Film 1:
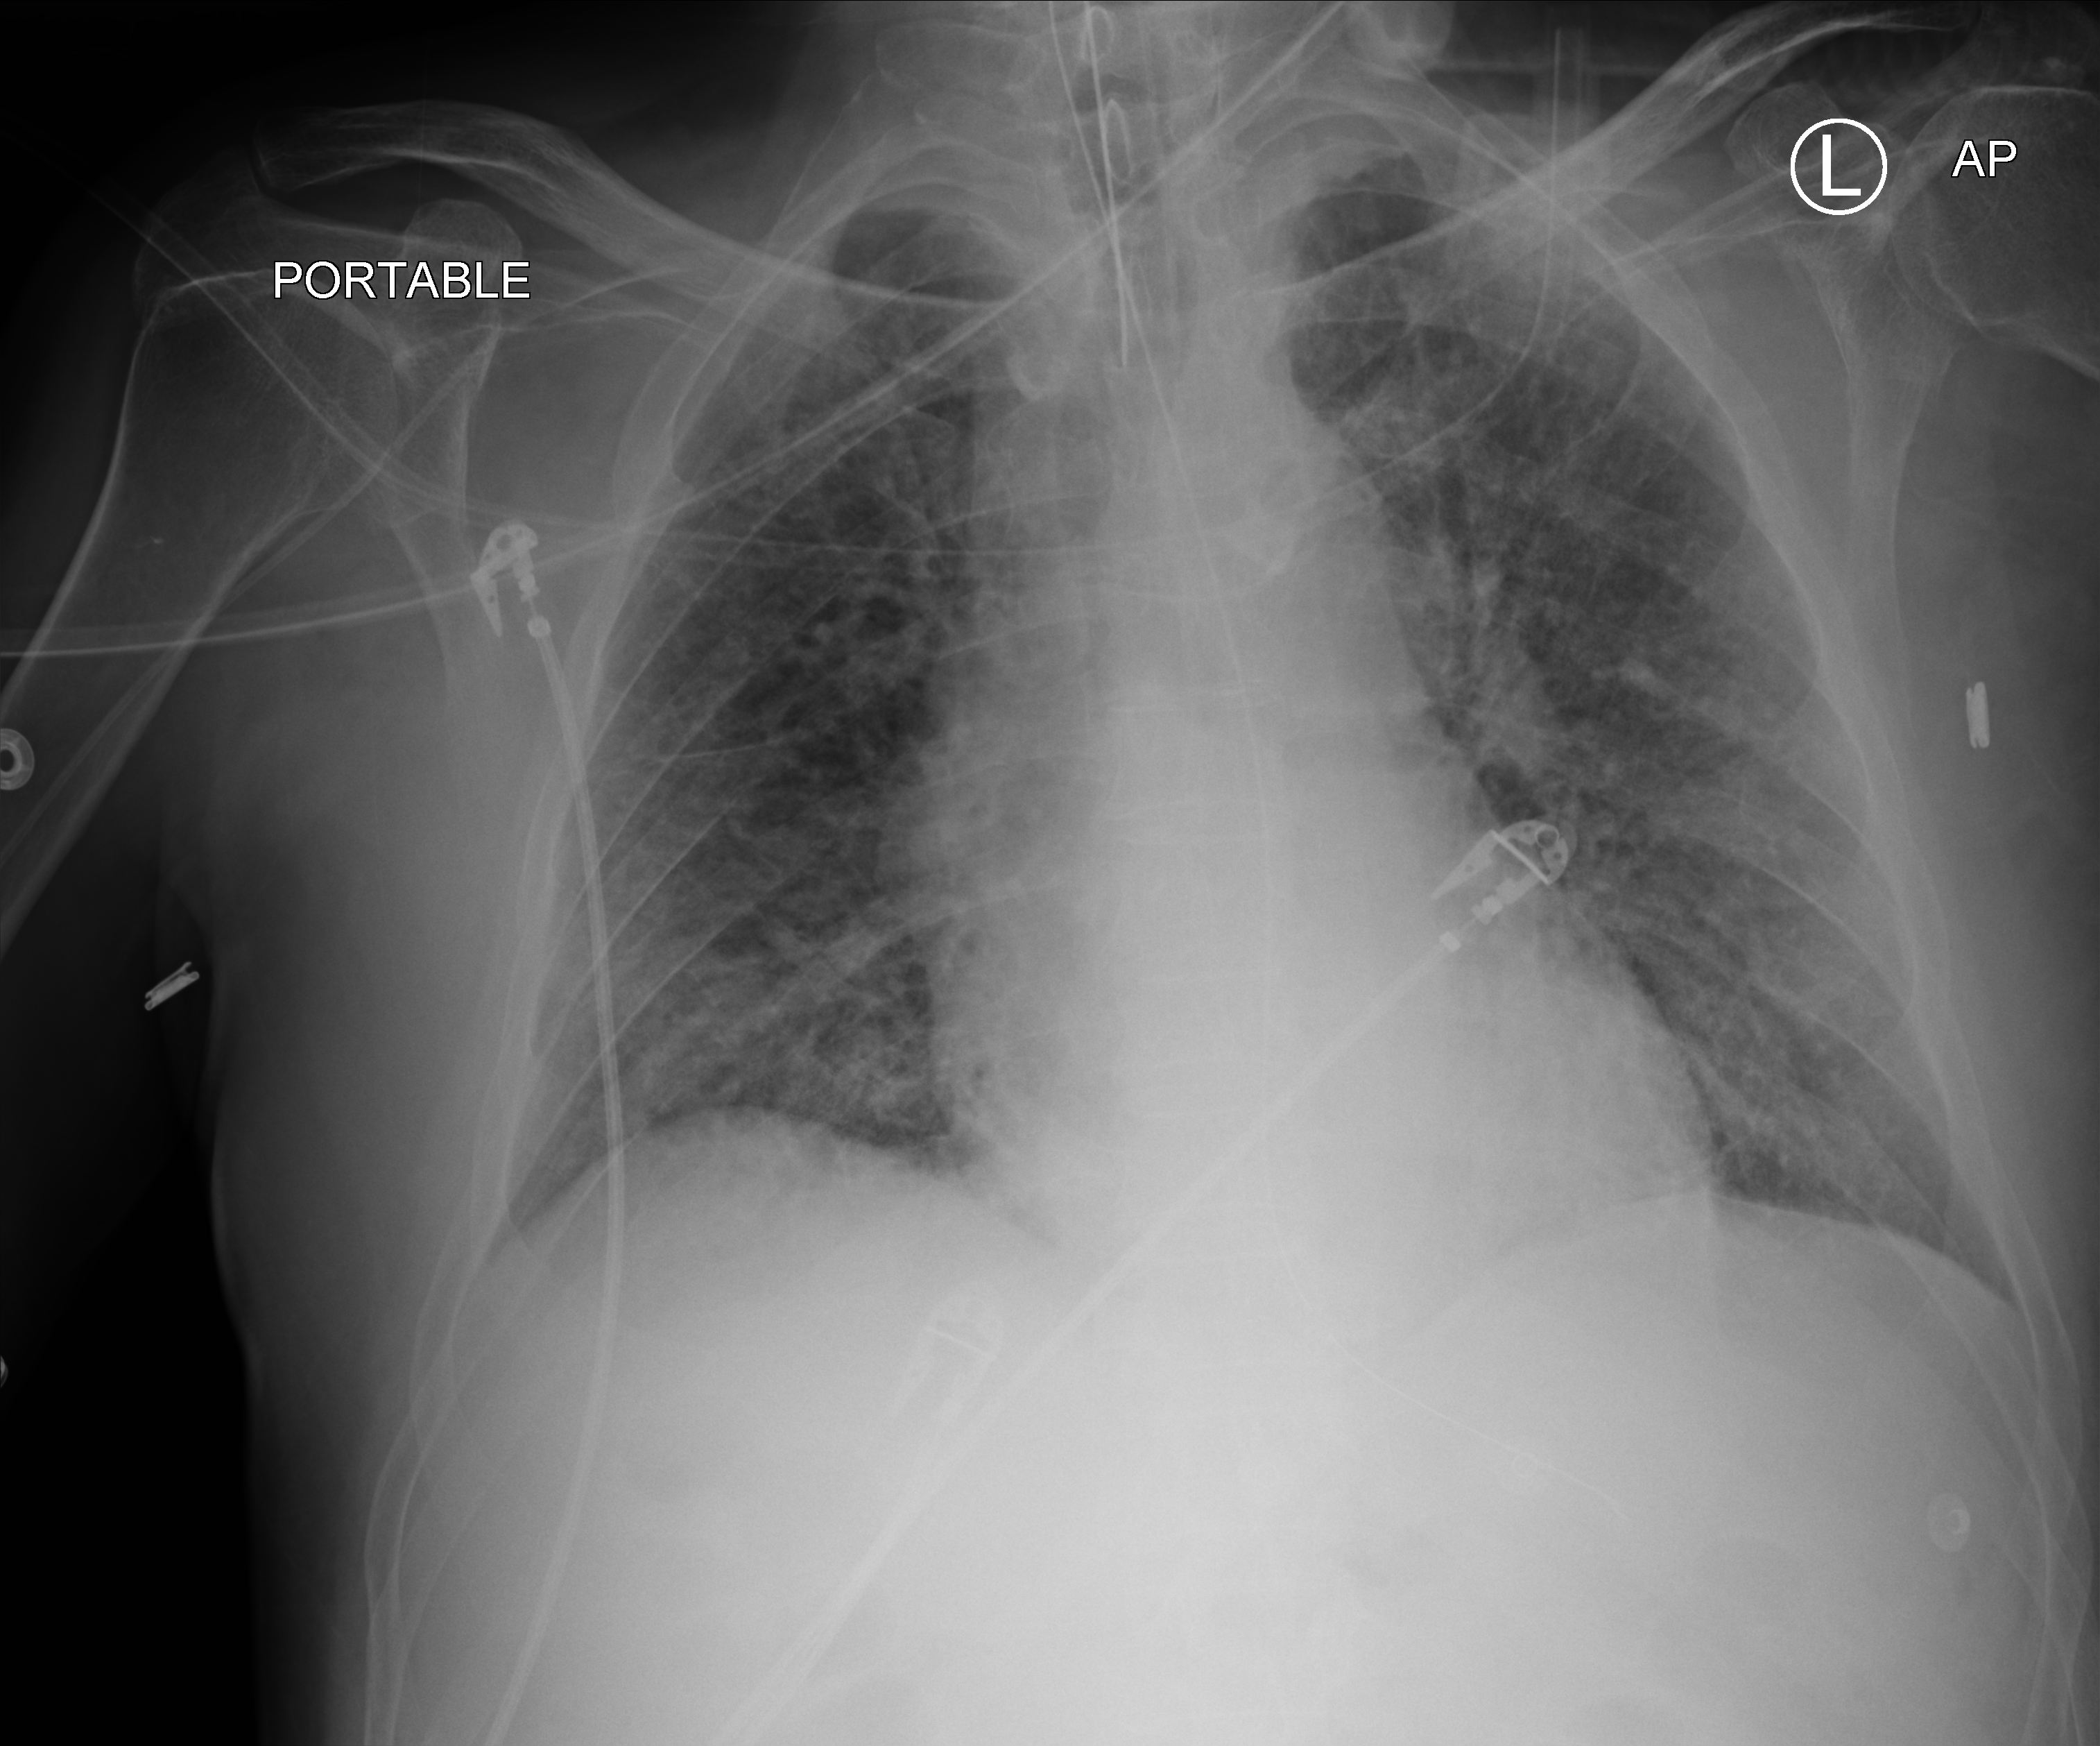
Frontal chest film.
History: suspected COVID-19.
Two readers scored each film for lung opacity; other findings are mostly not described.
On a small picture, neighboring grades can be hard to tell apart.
Right lung: one reader saw ground-glass opacity, involving under 25%; the other saw mixed opacity, mostly ground-glass, involving 25–50%. Left lung: one reader saw ground-glass opacity, involving 25–50%; the other saw mixed opacity, mostly ground-glass, involving 25–50%.
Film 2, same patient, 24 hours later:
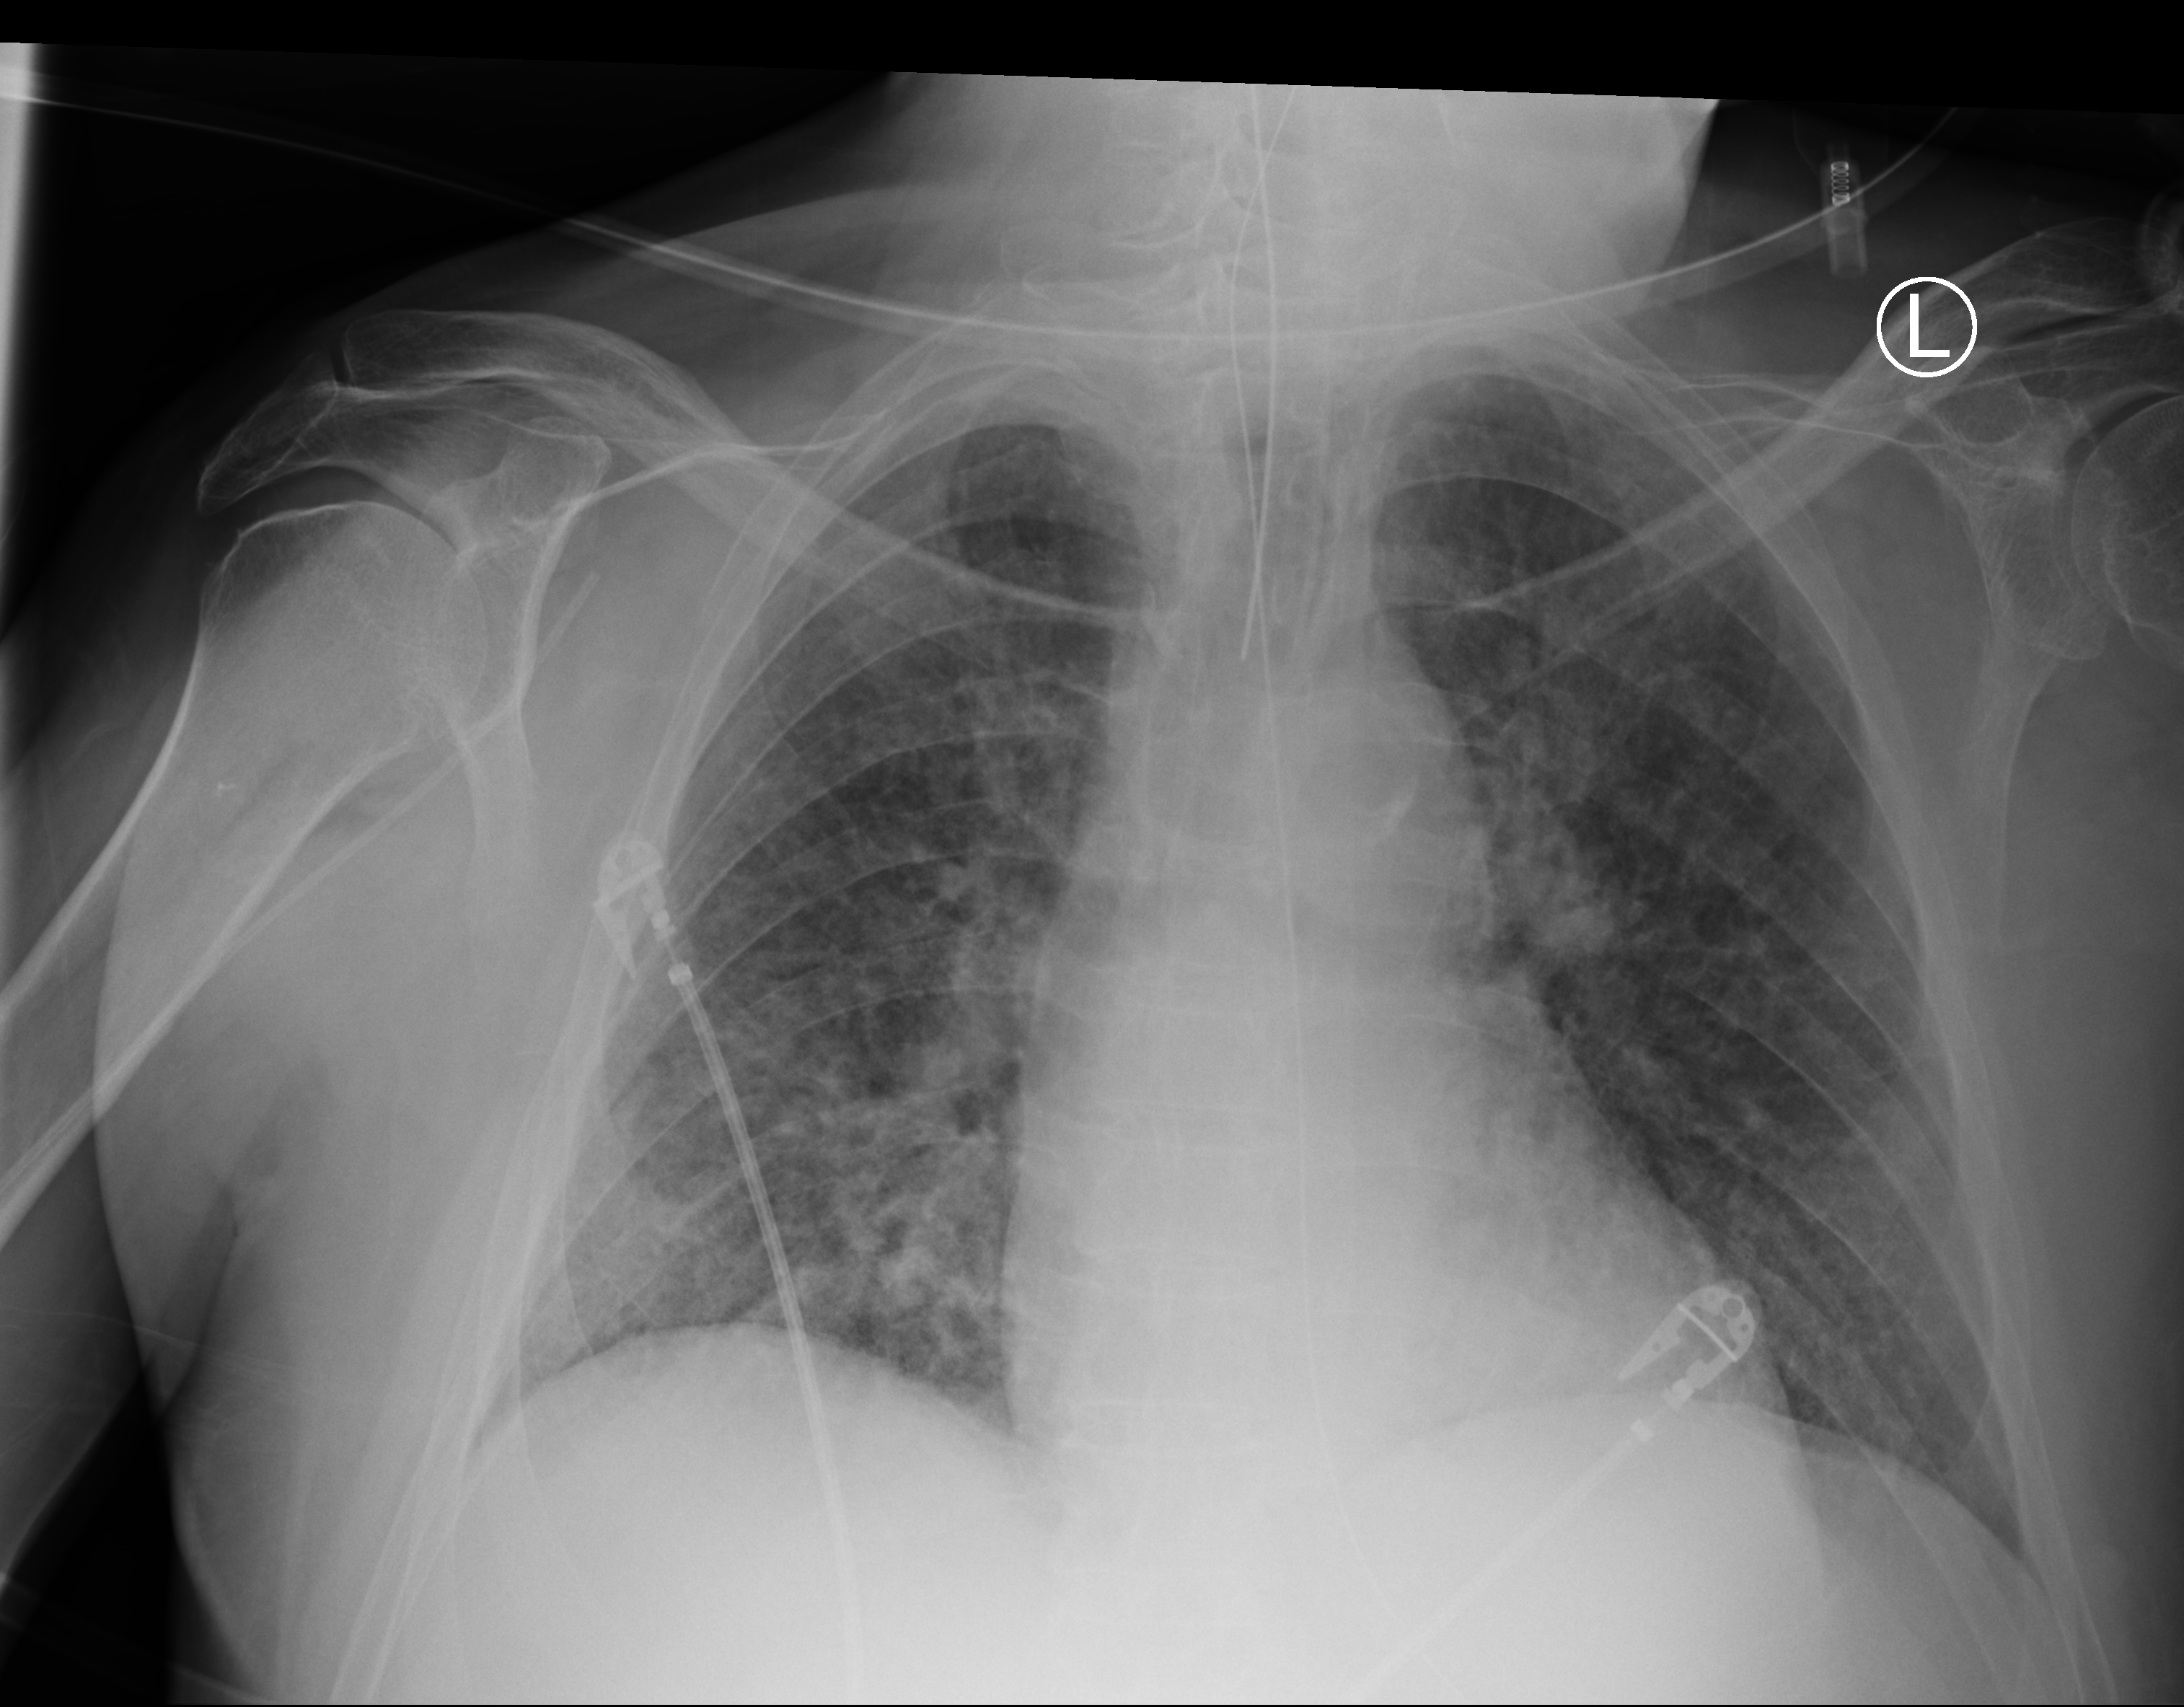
Right lung: mixed opacity, mostly ground-glass, involving 25–75% (readers differ). Left lung: one reader saw ground-glass opacity, involving 25–50%; the other saw mixed opacity, mostly ground-glass, involving 51–75%.
From the first film to the last, mean total extent rose from 3.5 to 5 of 8.